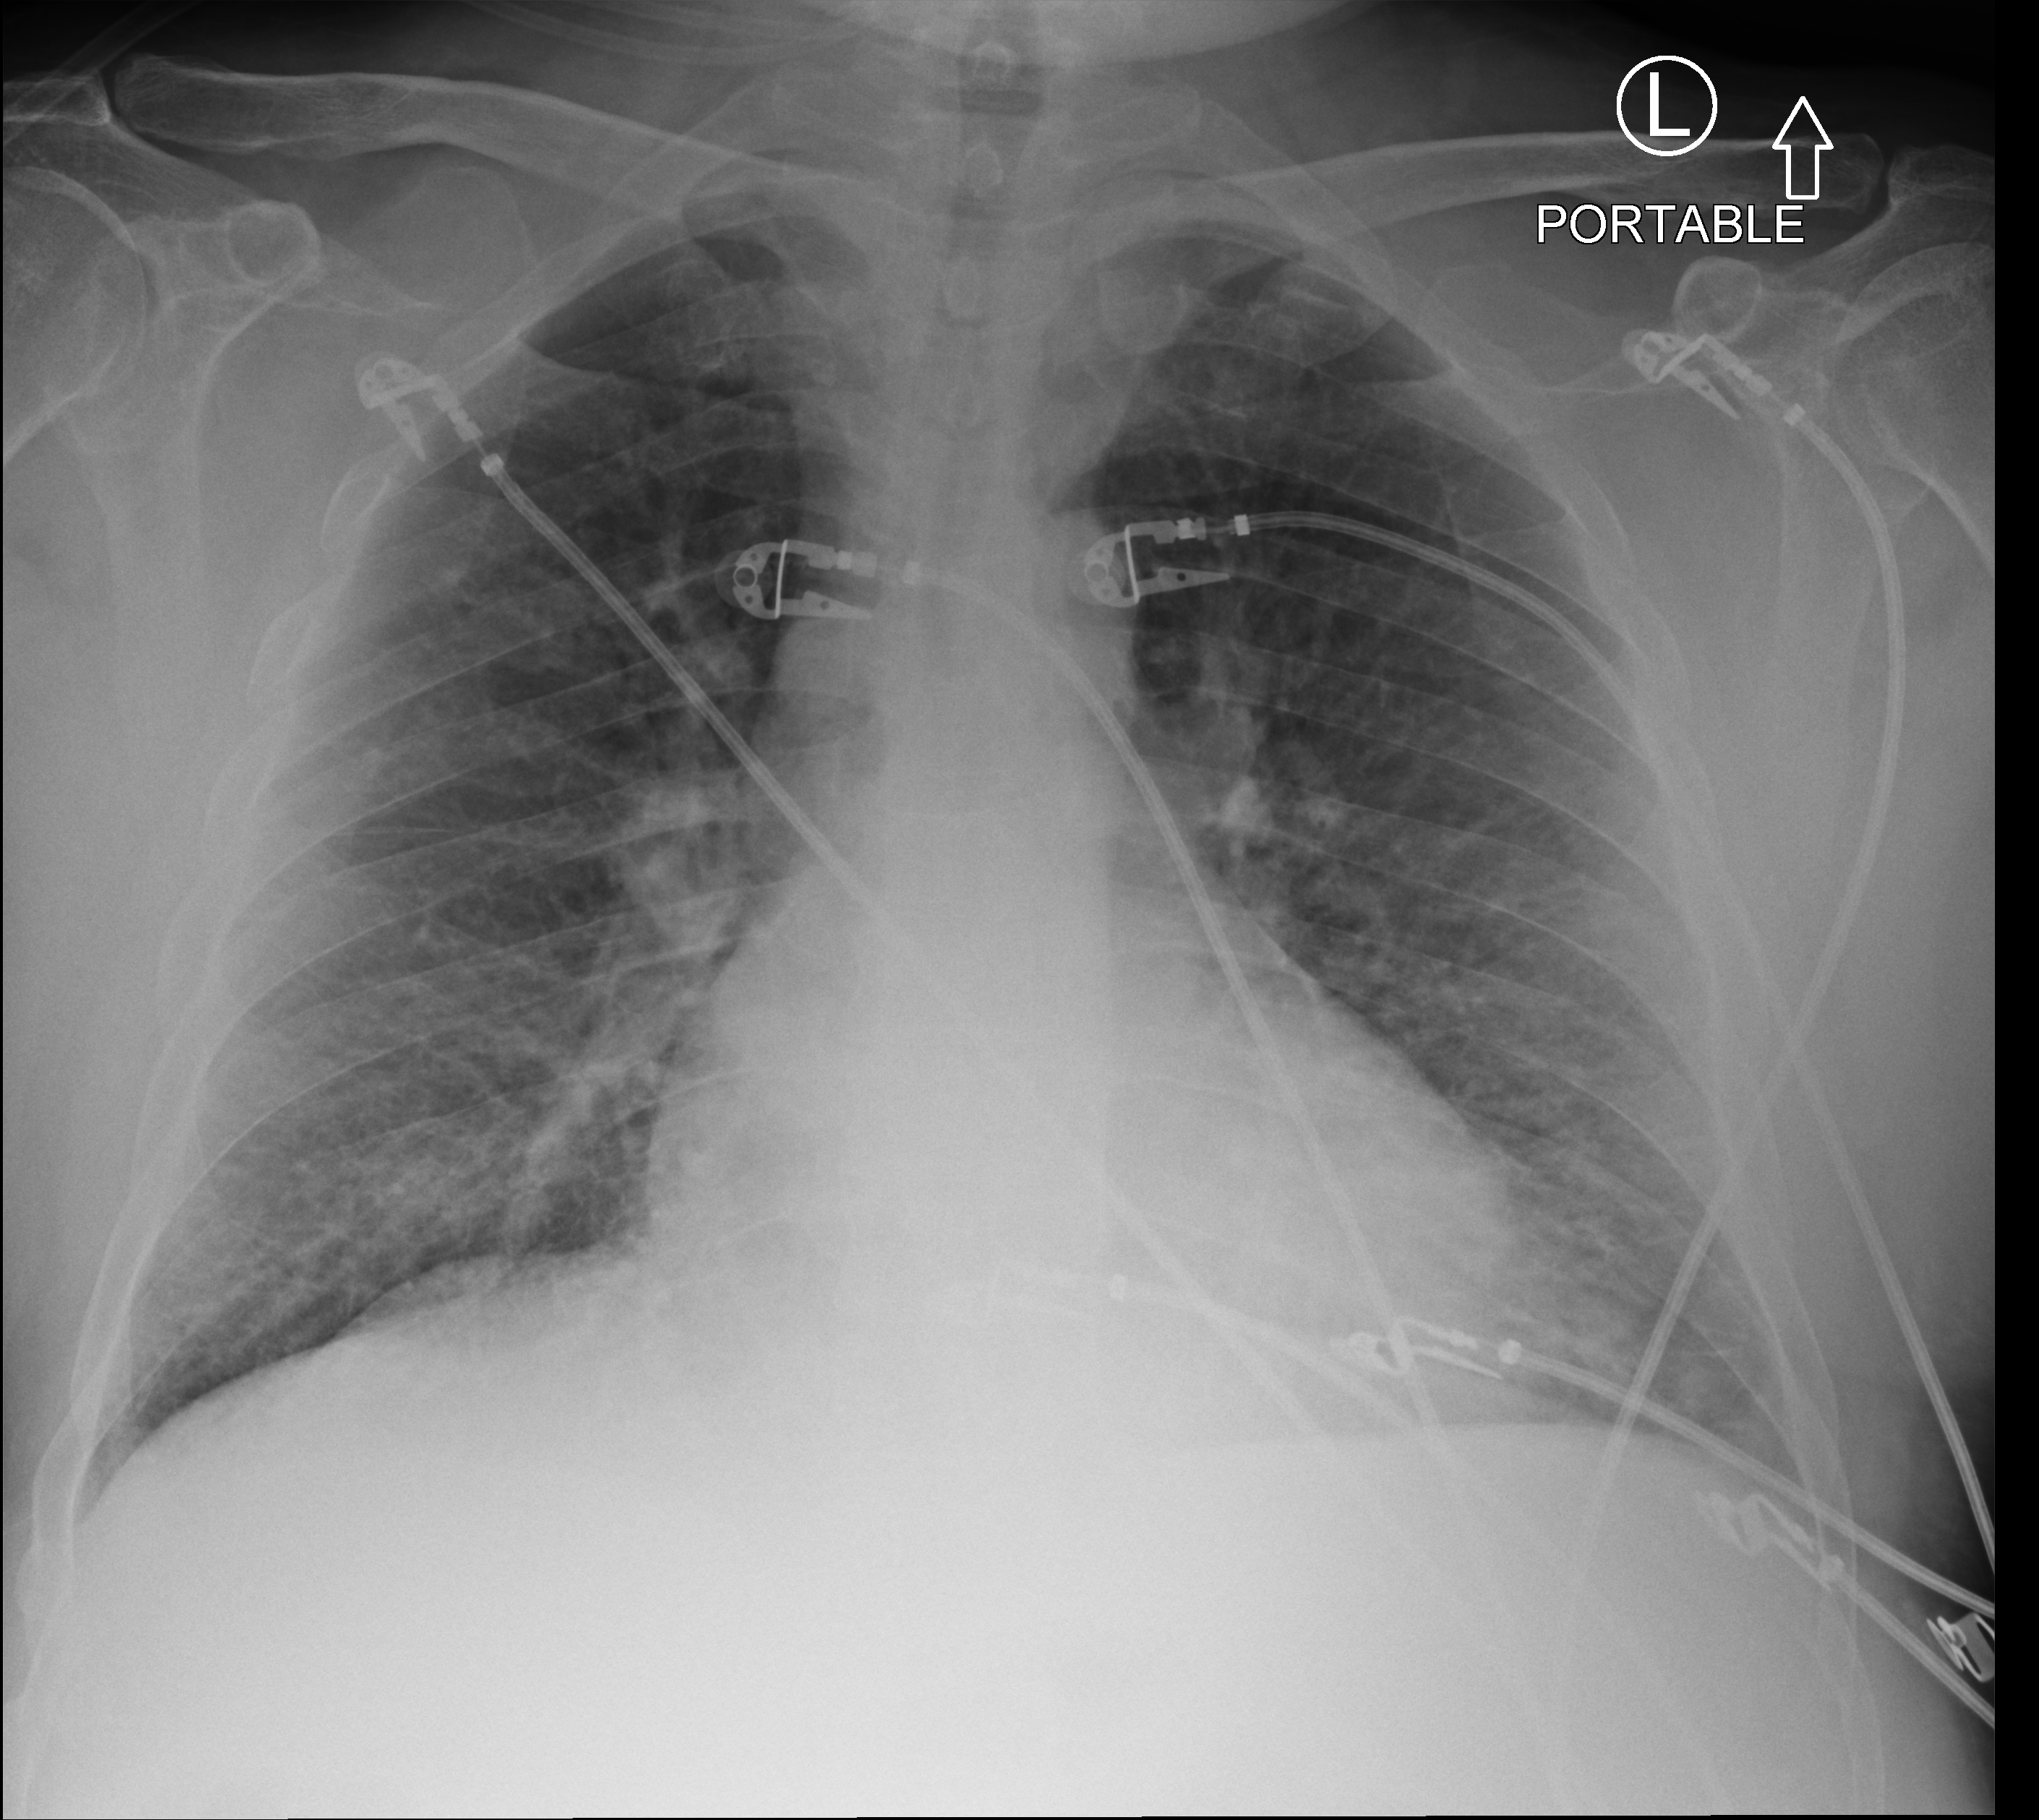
Frontal chest film.
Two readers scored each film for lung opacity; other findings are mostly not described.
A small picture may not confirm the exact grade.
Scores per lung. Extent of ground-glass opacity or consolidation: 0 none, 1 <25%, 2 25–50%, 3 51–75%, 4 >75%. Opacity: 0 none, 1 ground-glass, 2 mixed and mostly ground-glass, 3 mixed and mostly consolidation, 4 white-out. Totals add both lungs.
Reader 1: extent right 2, left 2 (total 4); opacity right 1, left 1 (total 2).
Reader 2: extent right 1, left 2 (total 3); opacity right 1, left 2 (total 3).